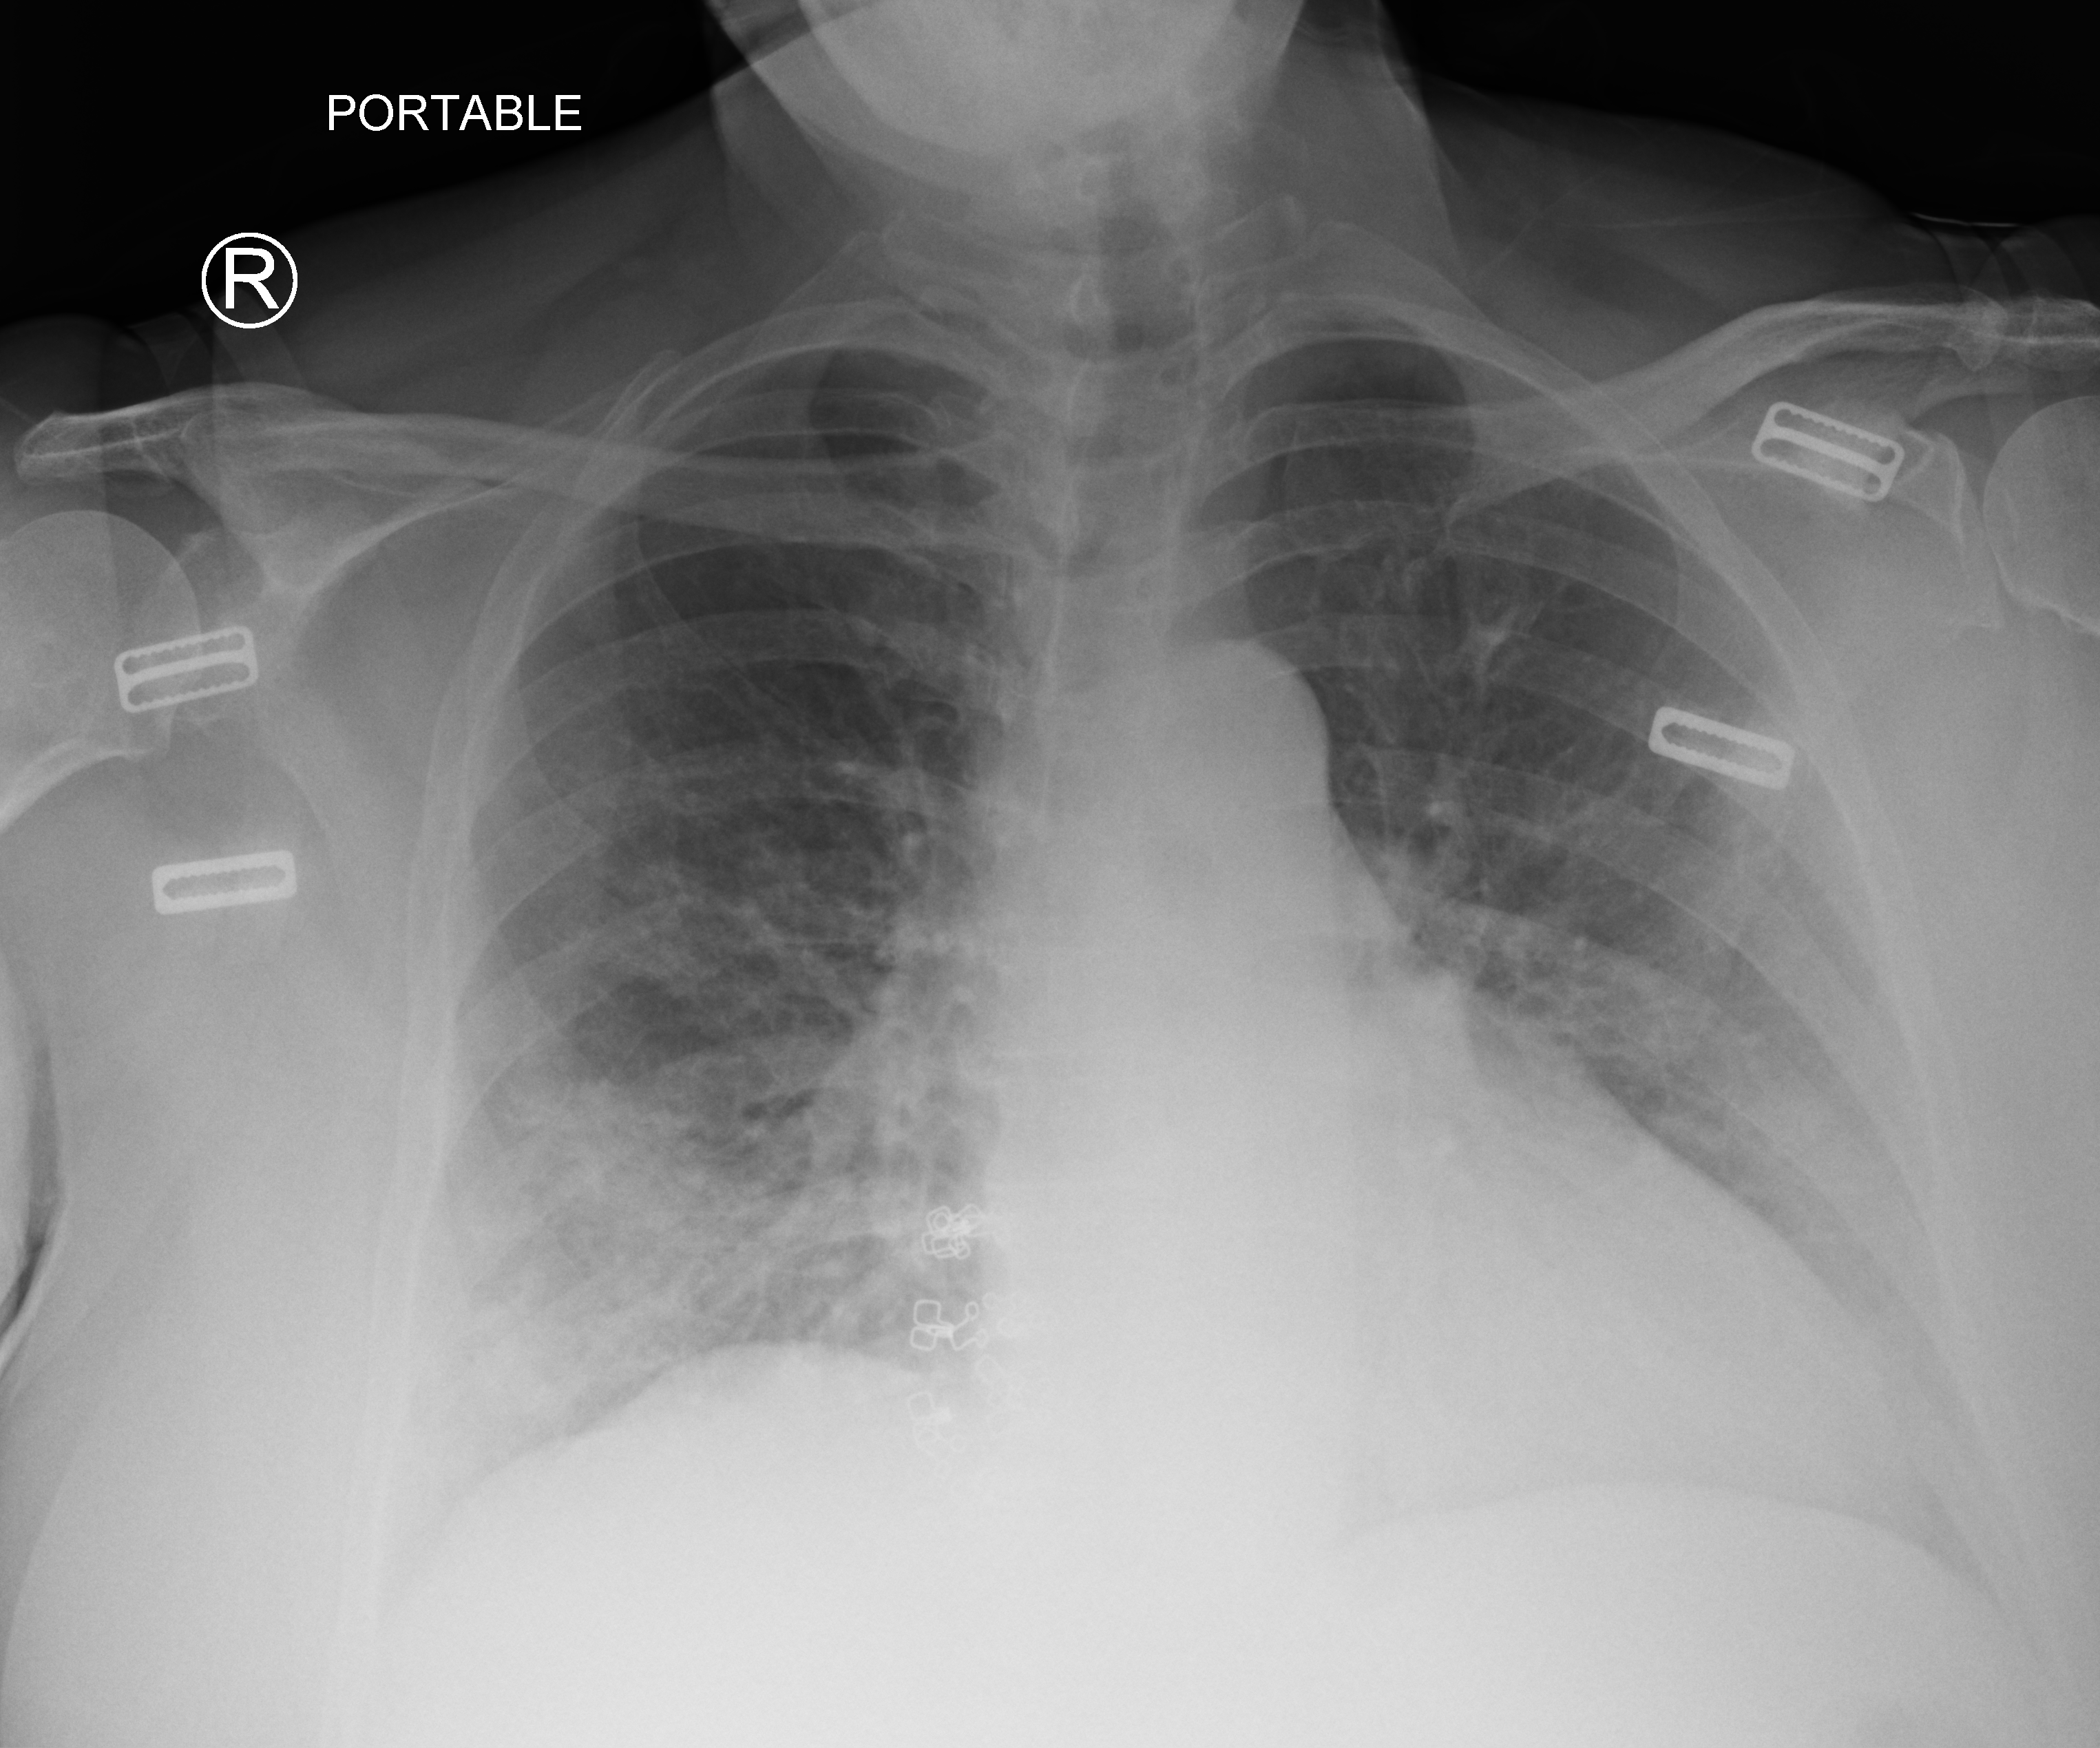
Chest X-ray, frontal view.
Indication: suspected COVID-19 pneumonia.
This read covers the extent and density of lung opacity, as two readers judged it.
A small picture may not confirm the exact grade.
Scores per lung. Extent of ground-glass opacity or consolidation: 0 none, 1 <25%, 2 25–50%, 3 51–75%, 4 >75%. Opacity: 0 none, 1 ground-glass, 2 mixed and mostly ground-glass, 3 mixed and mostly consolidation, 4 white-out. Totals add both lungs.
Reader 1: extent right 3, left 3 (total 6); opacity right 2, left 2 (total 4).
Reader 2: extent right 2, left 3 (total 5); opacity right 2, left 2 (total 4).